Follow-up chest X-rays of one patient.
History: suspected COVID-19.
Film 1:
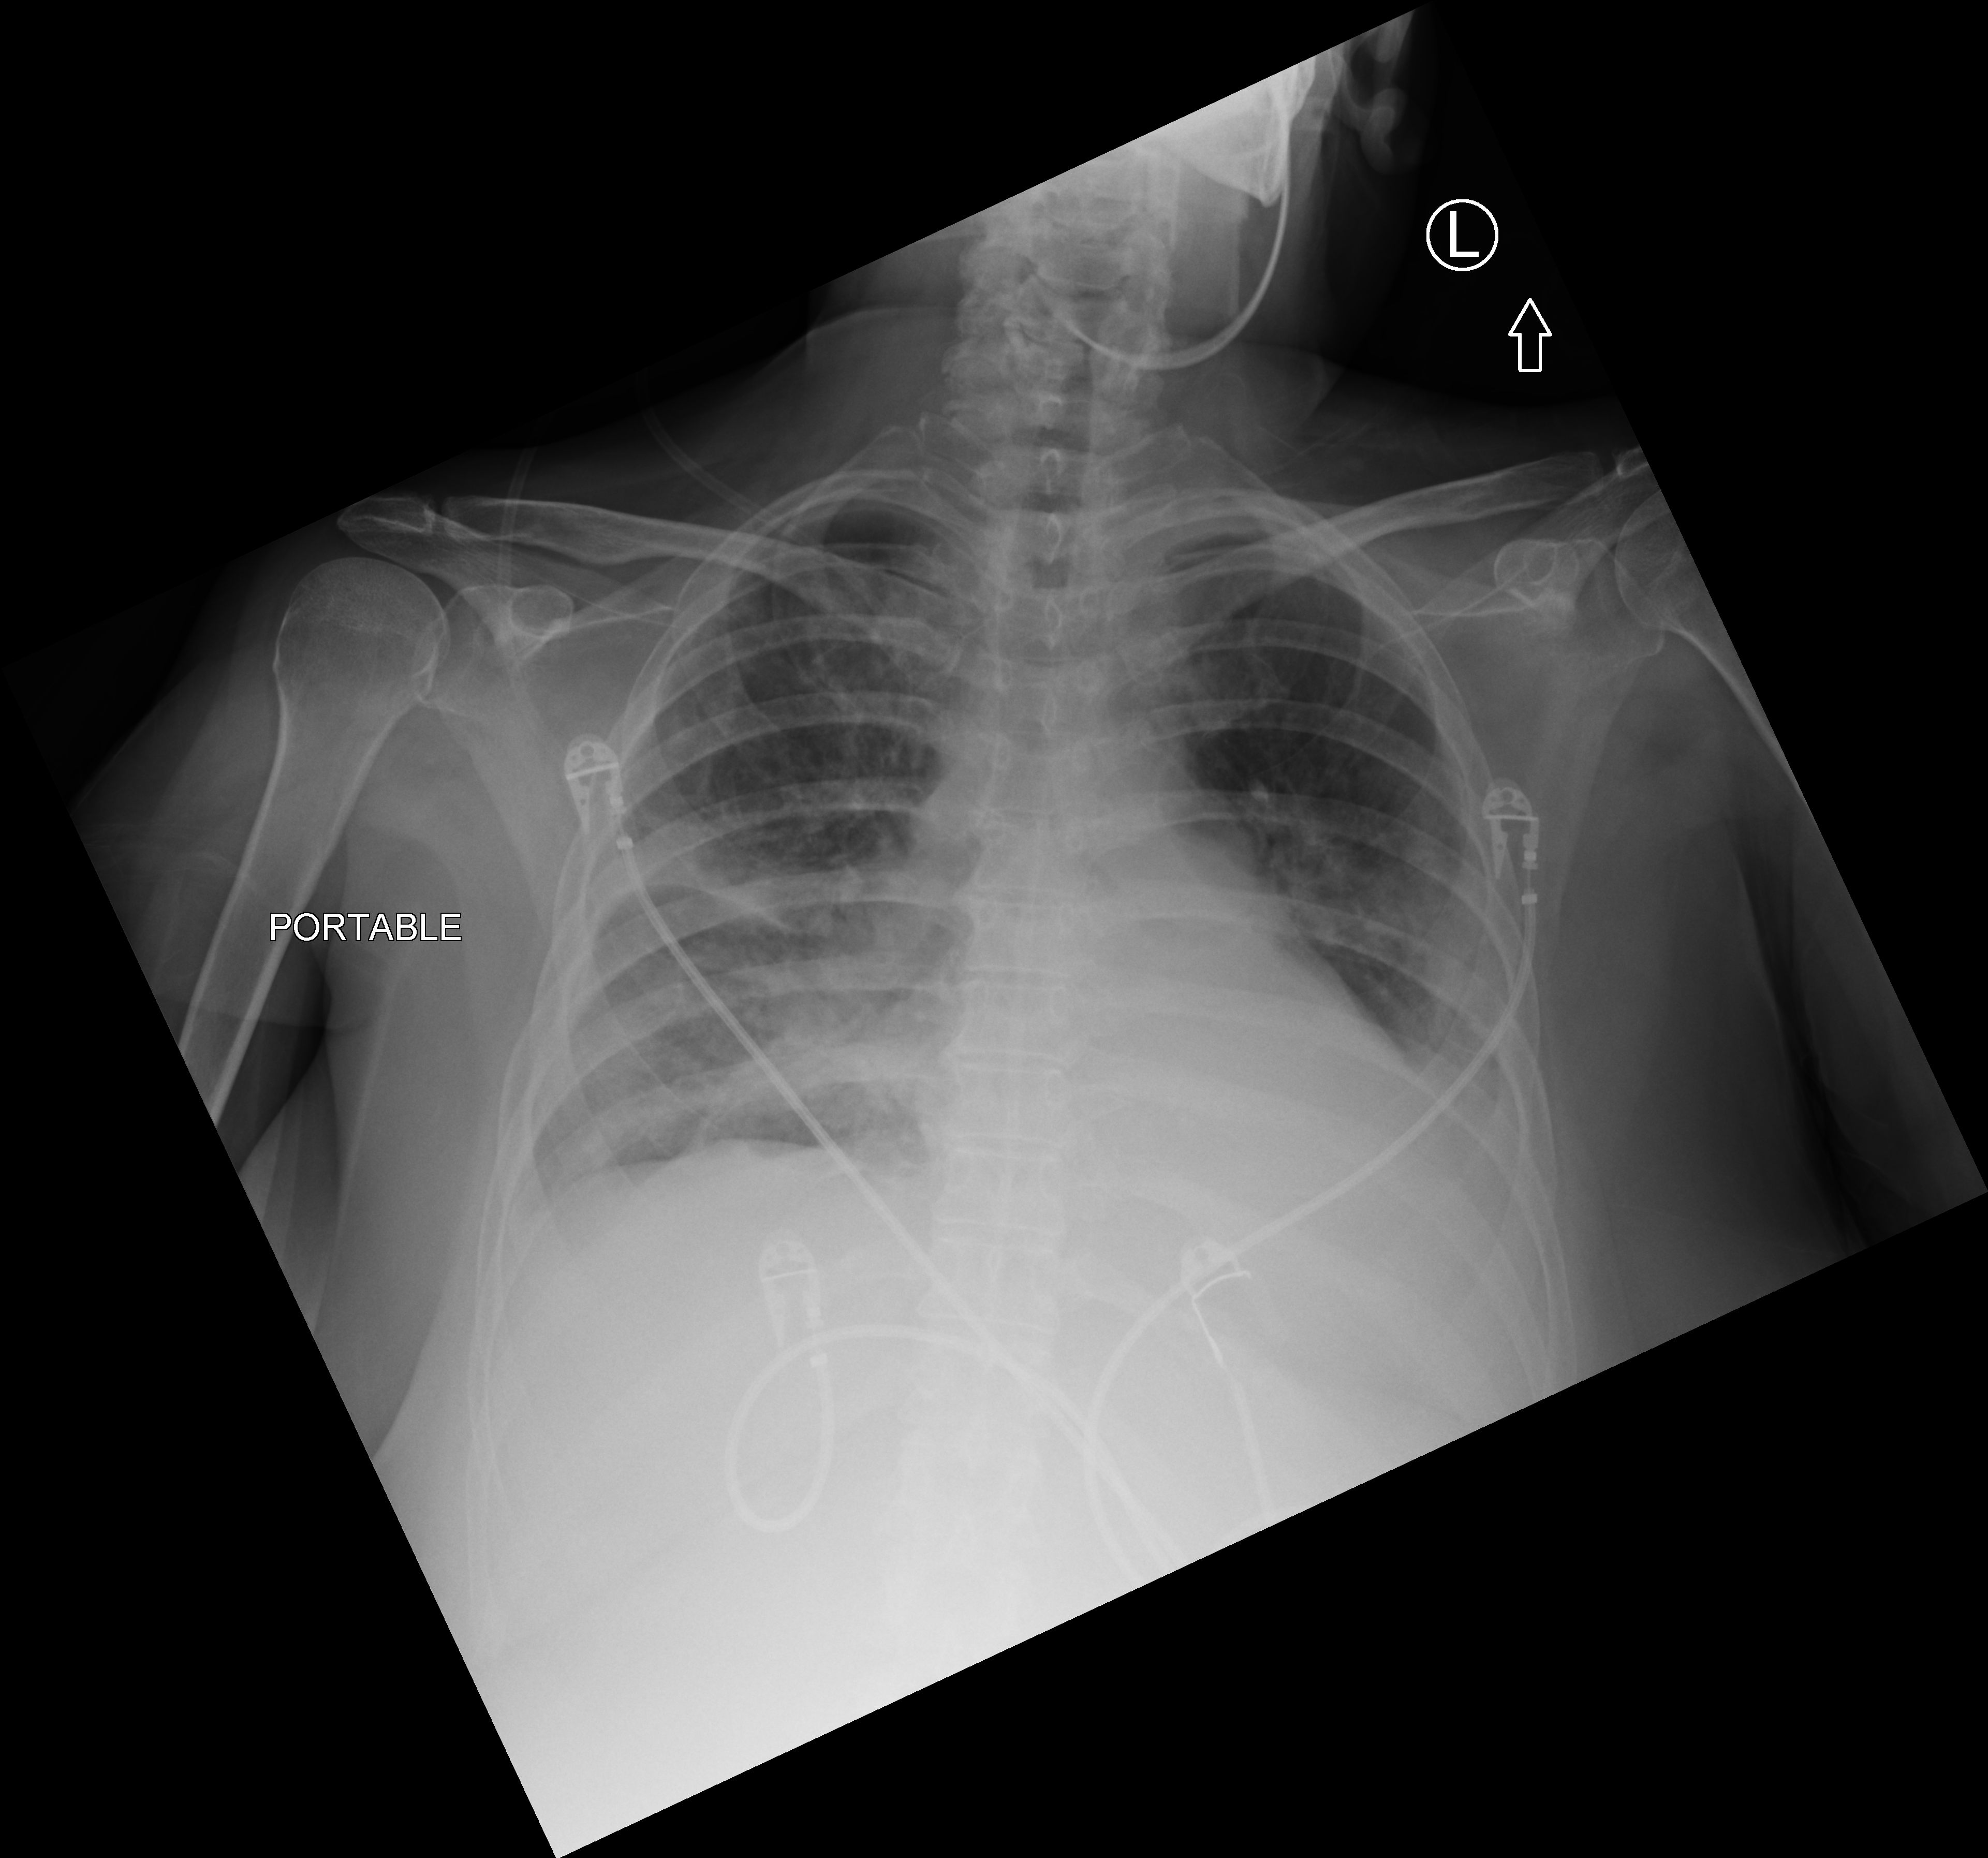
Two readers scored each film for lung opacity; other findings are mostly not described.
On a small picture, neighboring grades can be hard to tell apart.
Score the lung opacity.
Right lung: mixed opacity, mostly ground-glass, involving 25–50%. Left lung: one reader saw mixed opacity, mostly ground-glass, involving 25–50%; the other saw mixed opacity, mostly consolidation, involving 25–50%.
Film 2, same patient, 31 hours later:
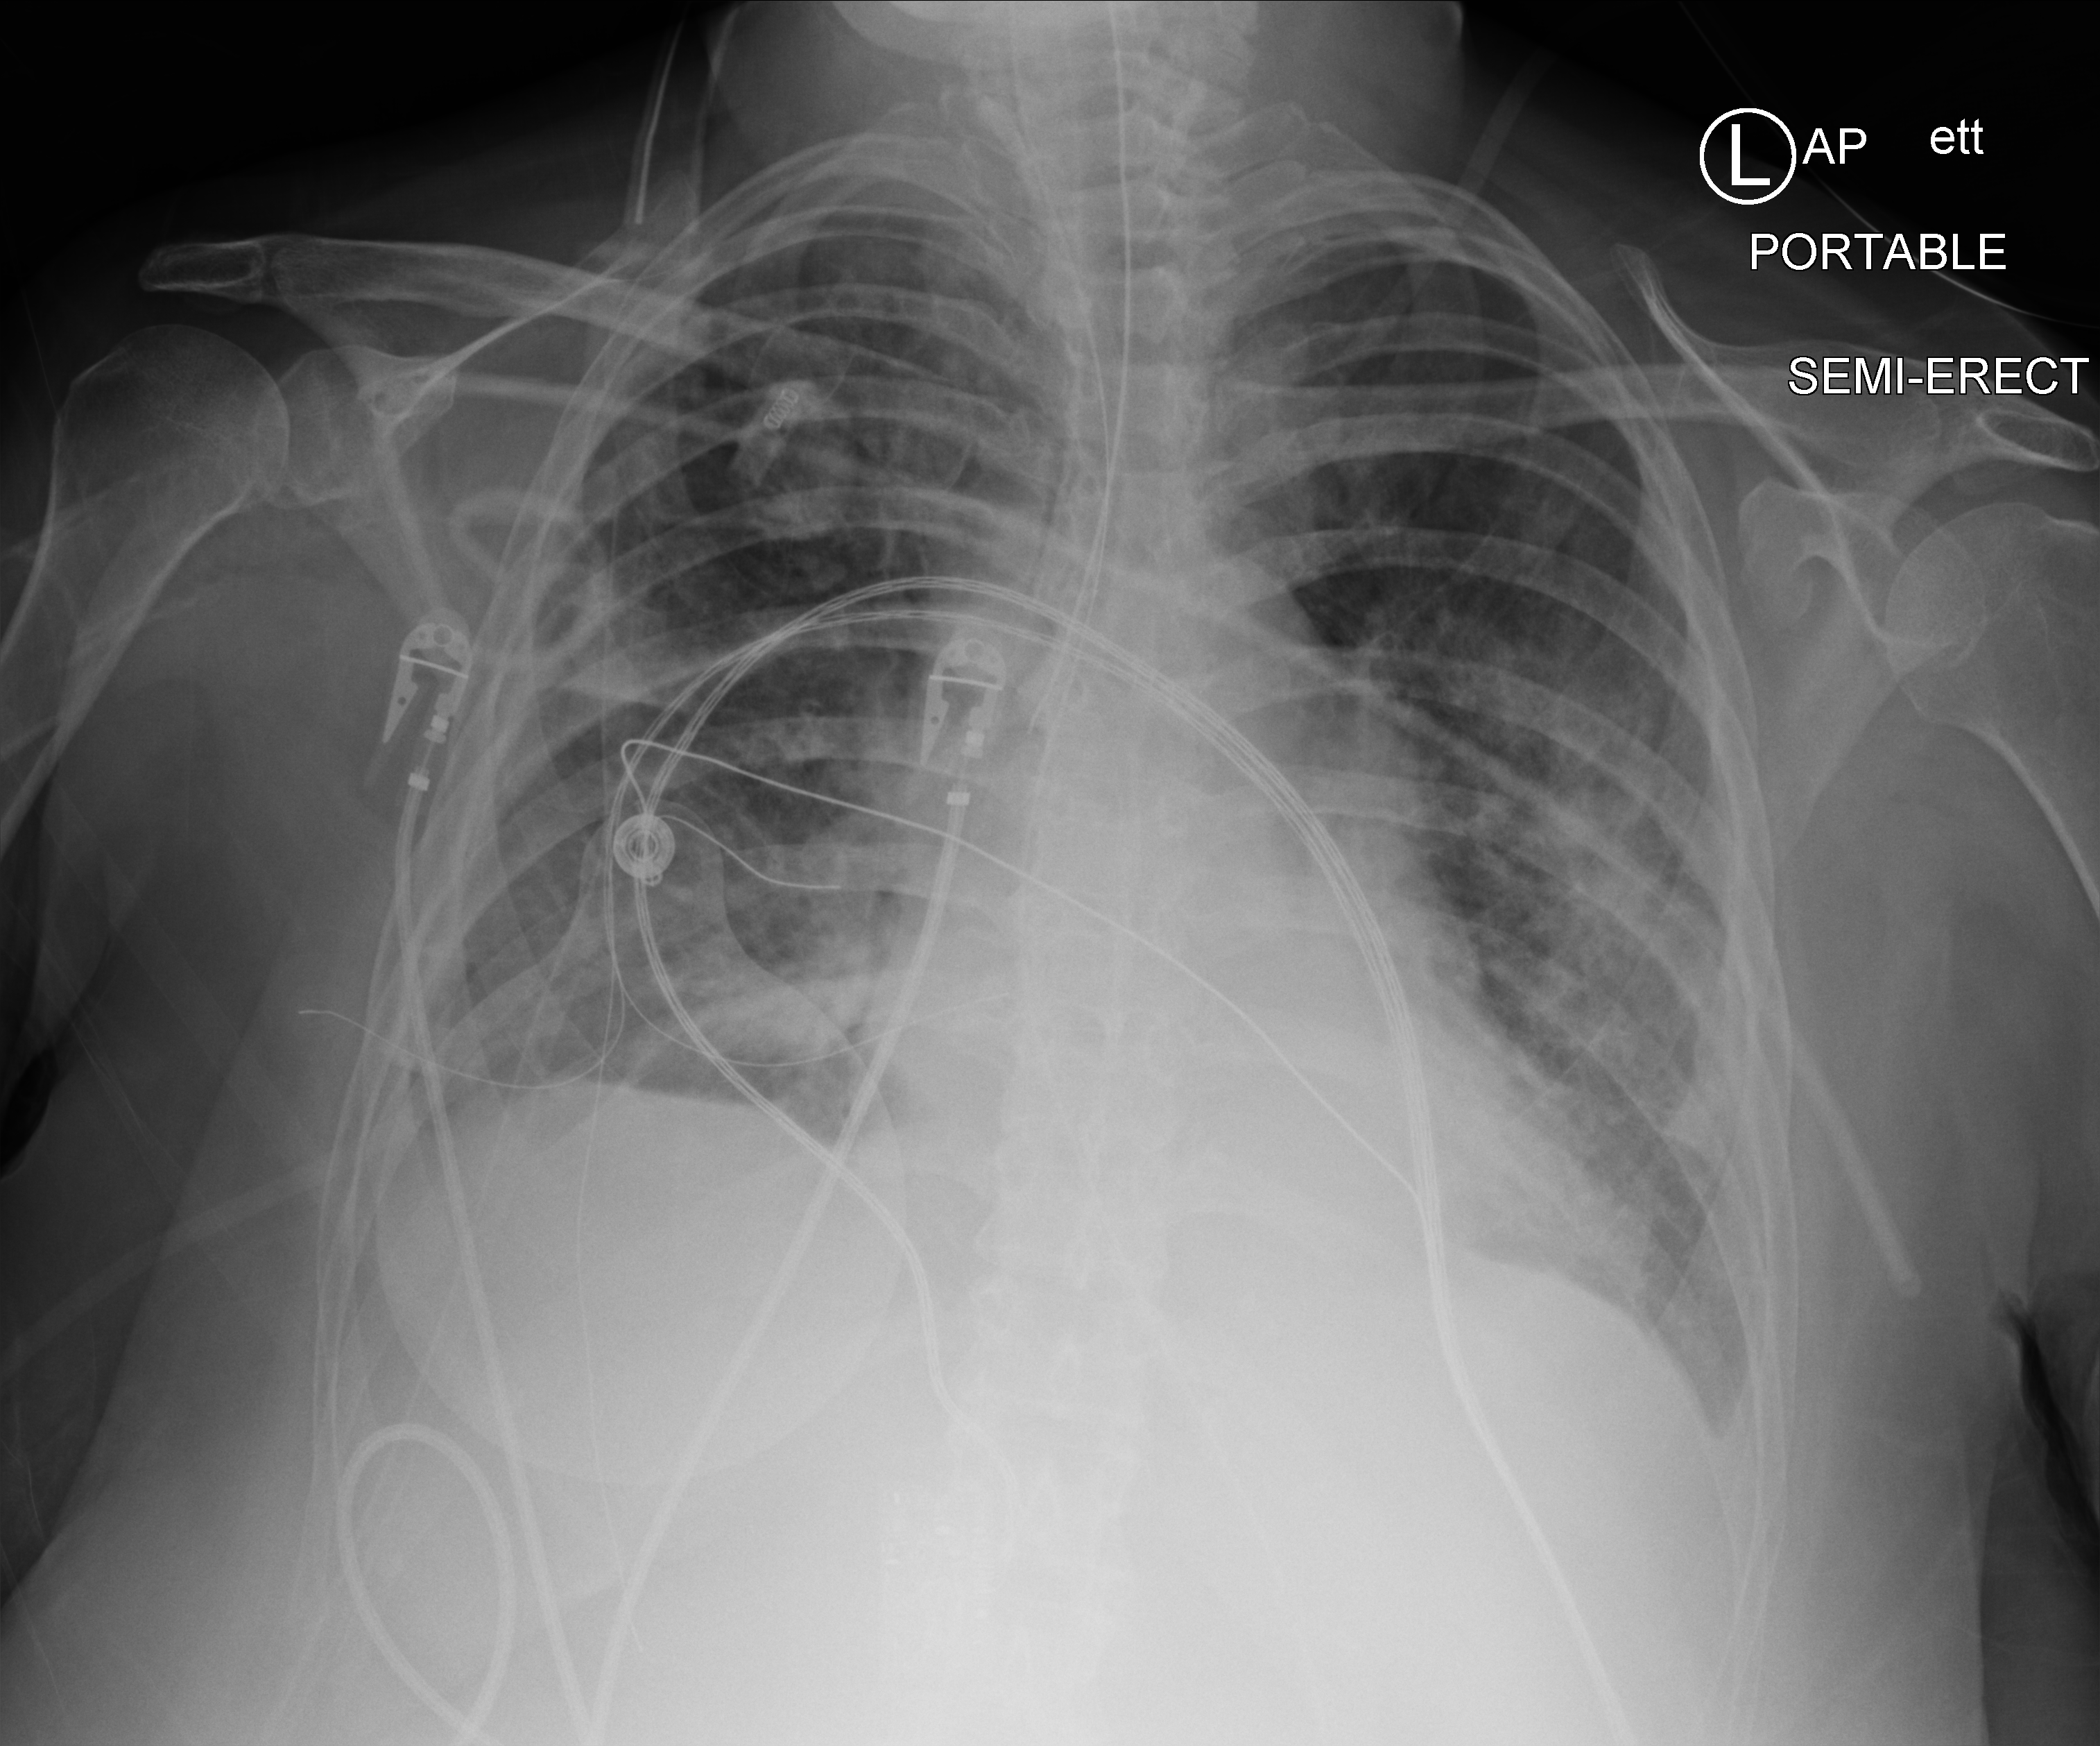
Right lung: mixed opacity, mostly ground-glass, involving 25–50%. Left lung: one reader saw mixed opacity, mostly ground-glass, involving 51–75%; the other saw mixed opacity, mostly consolidation, involving 51–75%.
From the first film to the last, mean total extent rose from 4 to 5 of 8.